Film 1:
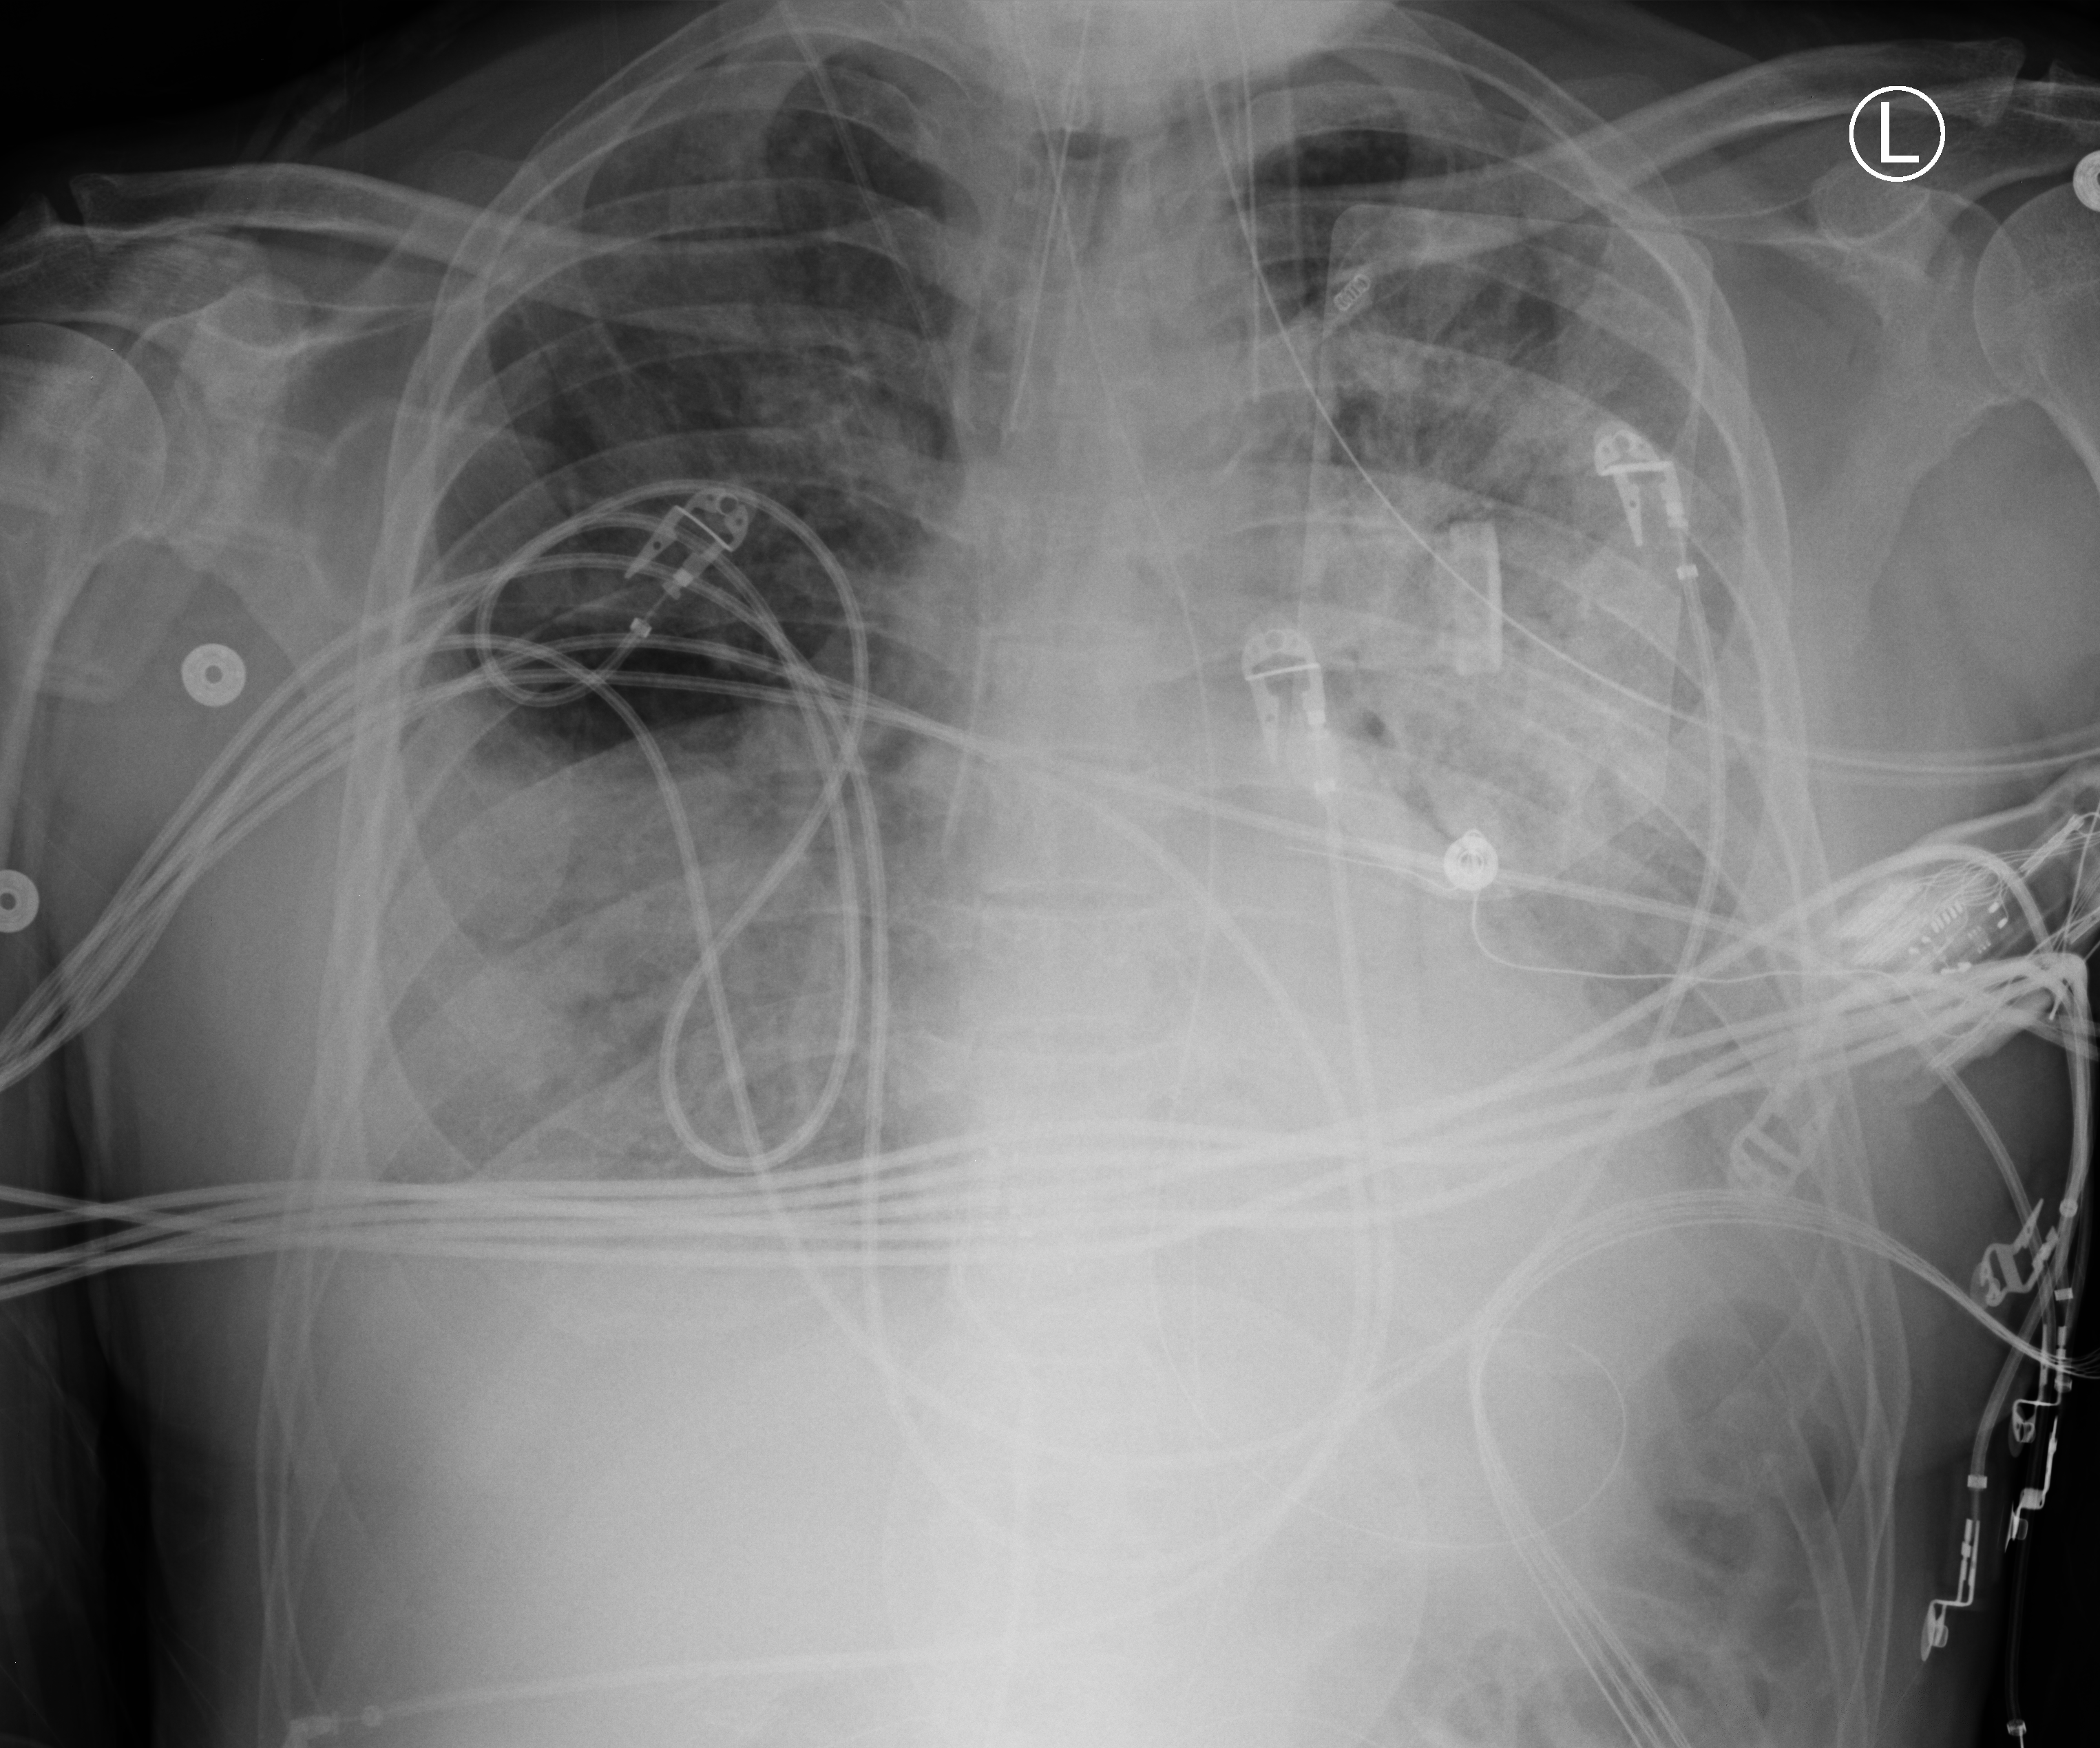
Chest X-ray, frontal view.
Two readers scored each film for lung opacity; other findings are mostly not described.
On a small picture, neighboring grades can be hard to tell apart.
Right lung: mixed opacity, mostly consolidation, involving 51–100% (readers differ). Left lung: mixed opacity, mostly consolidation, involving over 75%.
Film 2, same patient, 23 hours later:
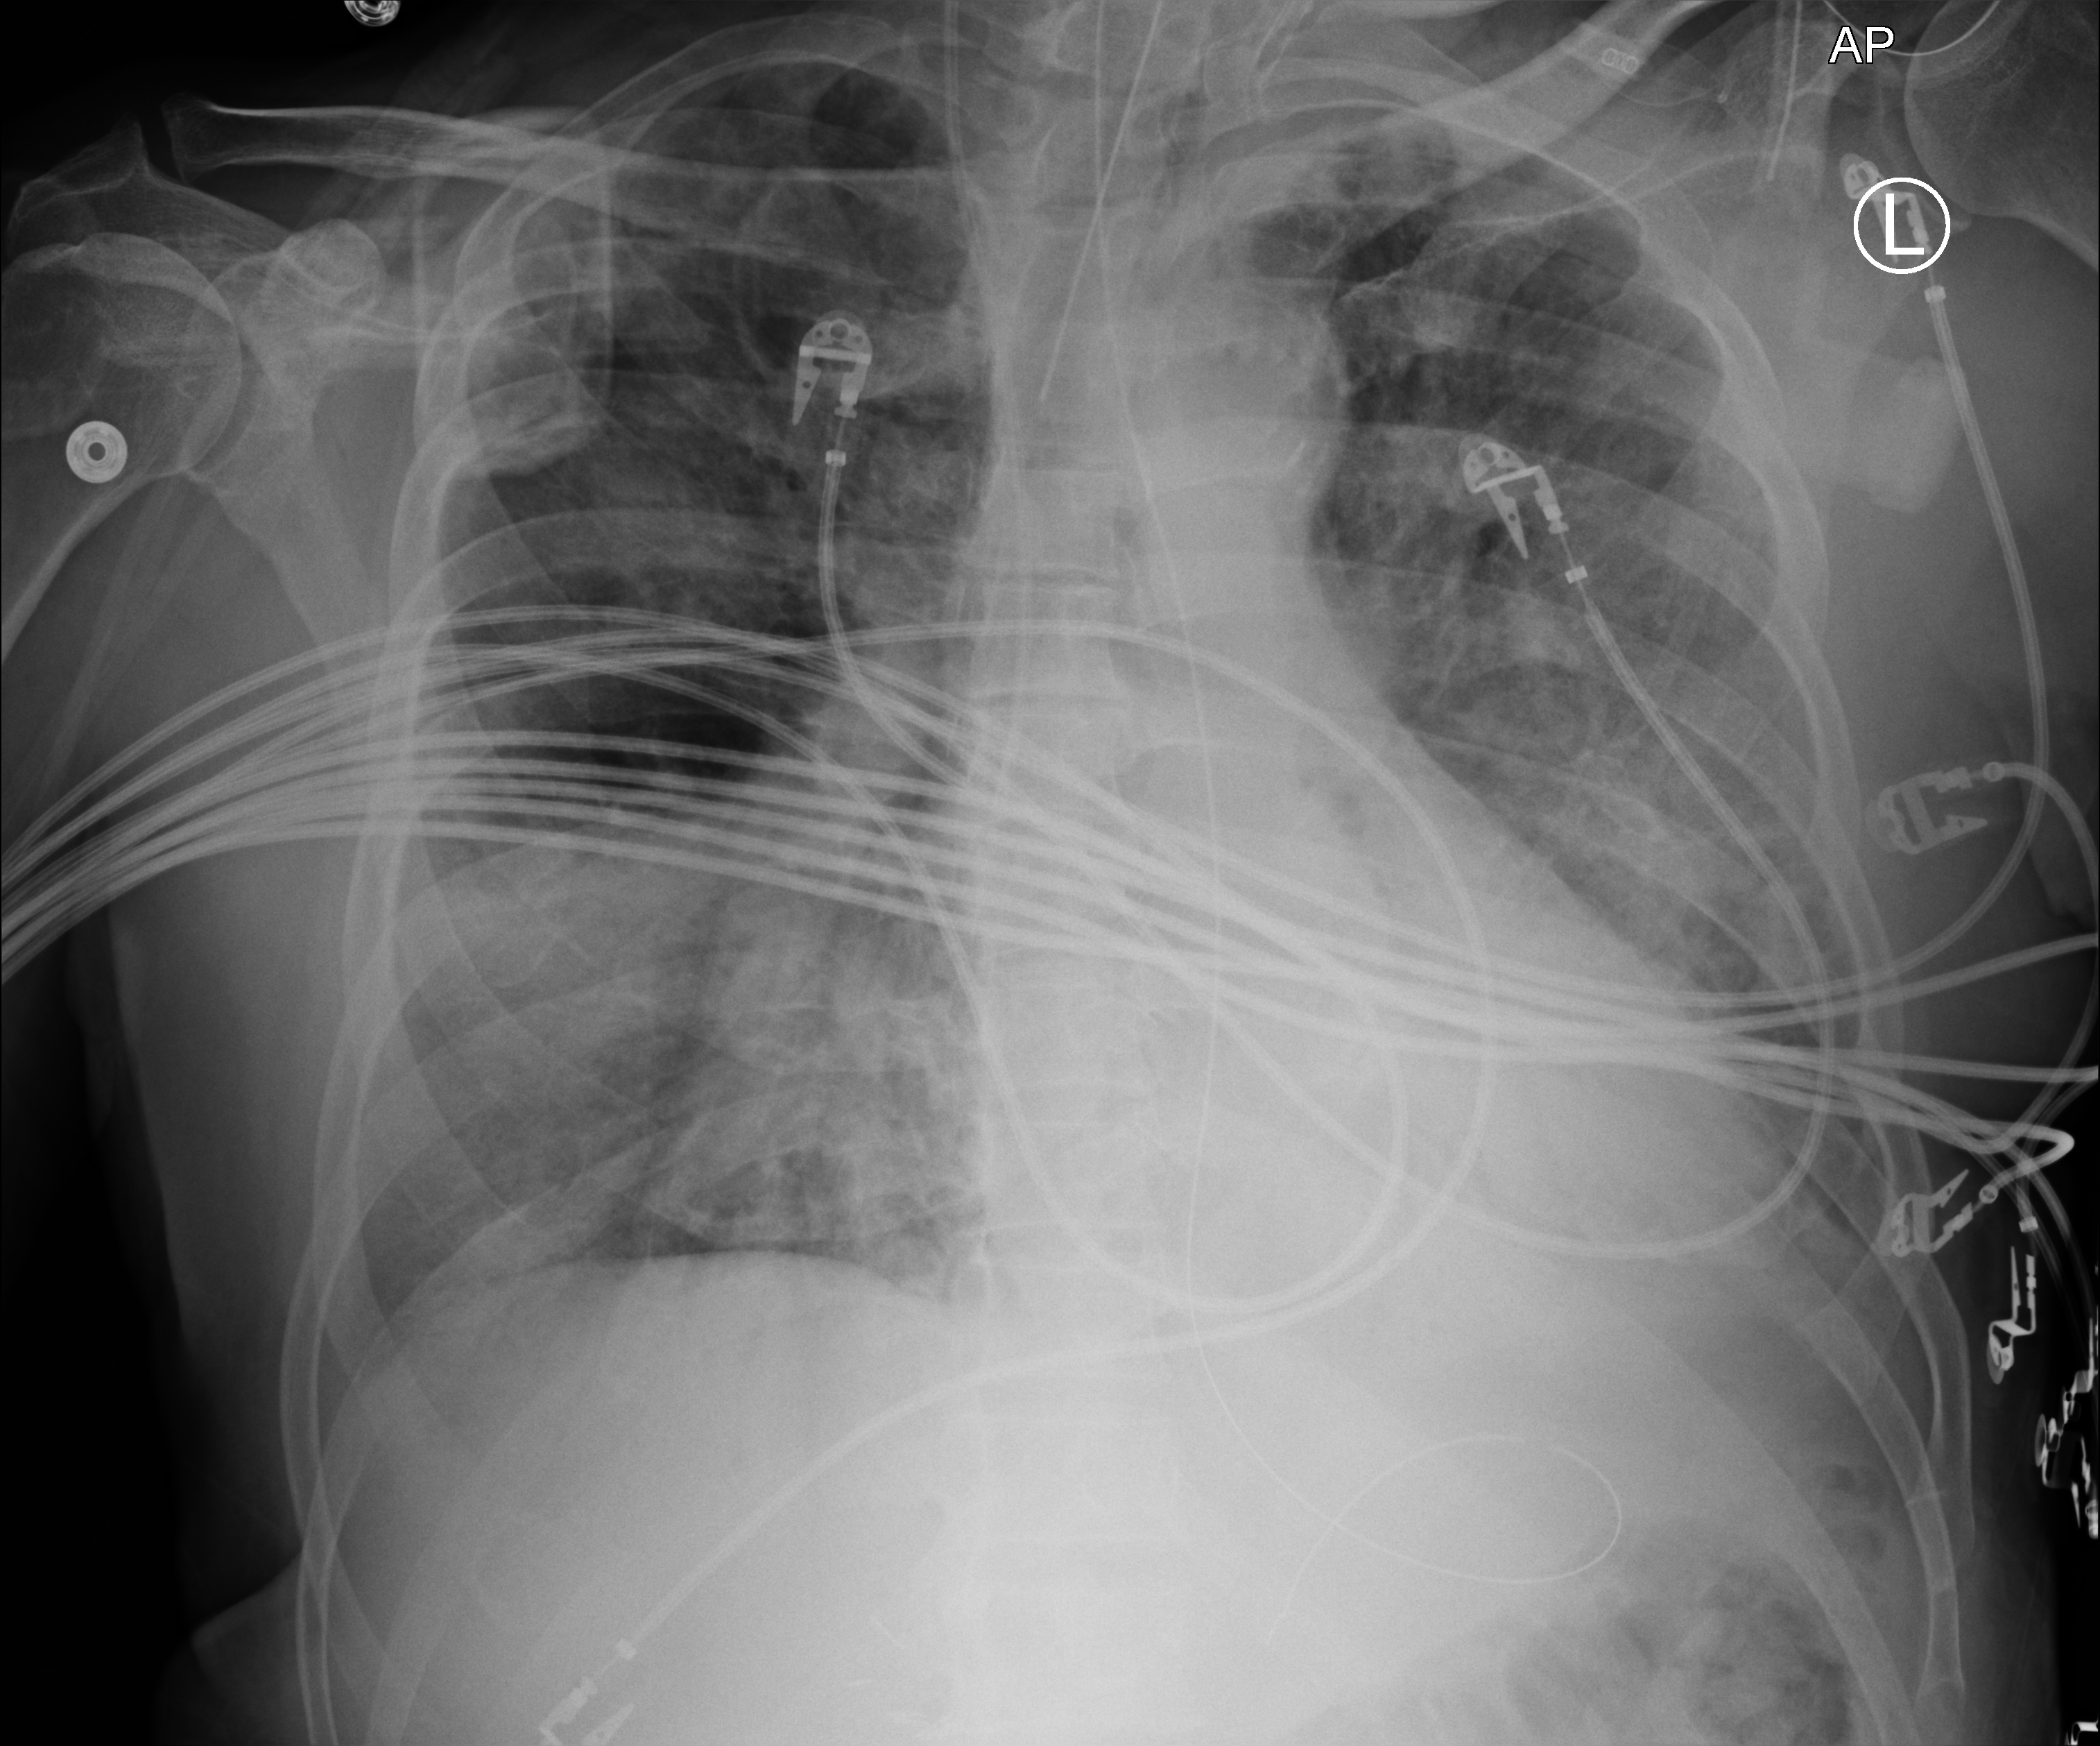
Right lung: mixed opacity, mostly ground-glass, involving 51–100% (readers differ). Left lung: mixed opacity, mostly ground-glass, involving over 75%.
Mean total extent is 7.5 of 8 on both the first and the last film.